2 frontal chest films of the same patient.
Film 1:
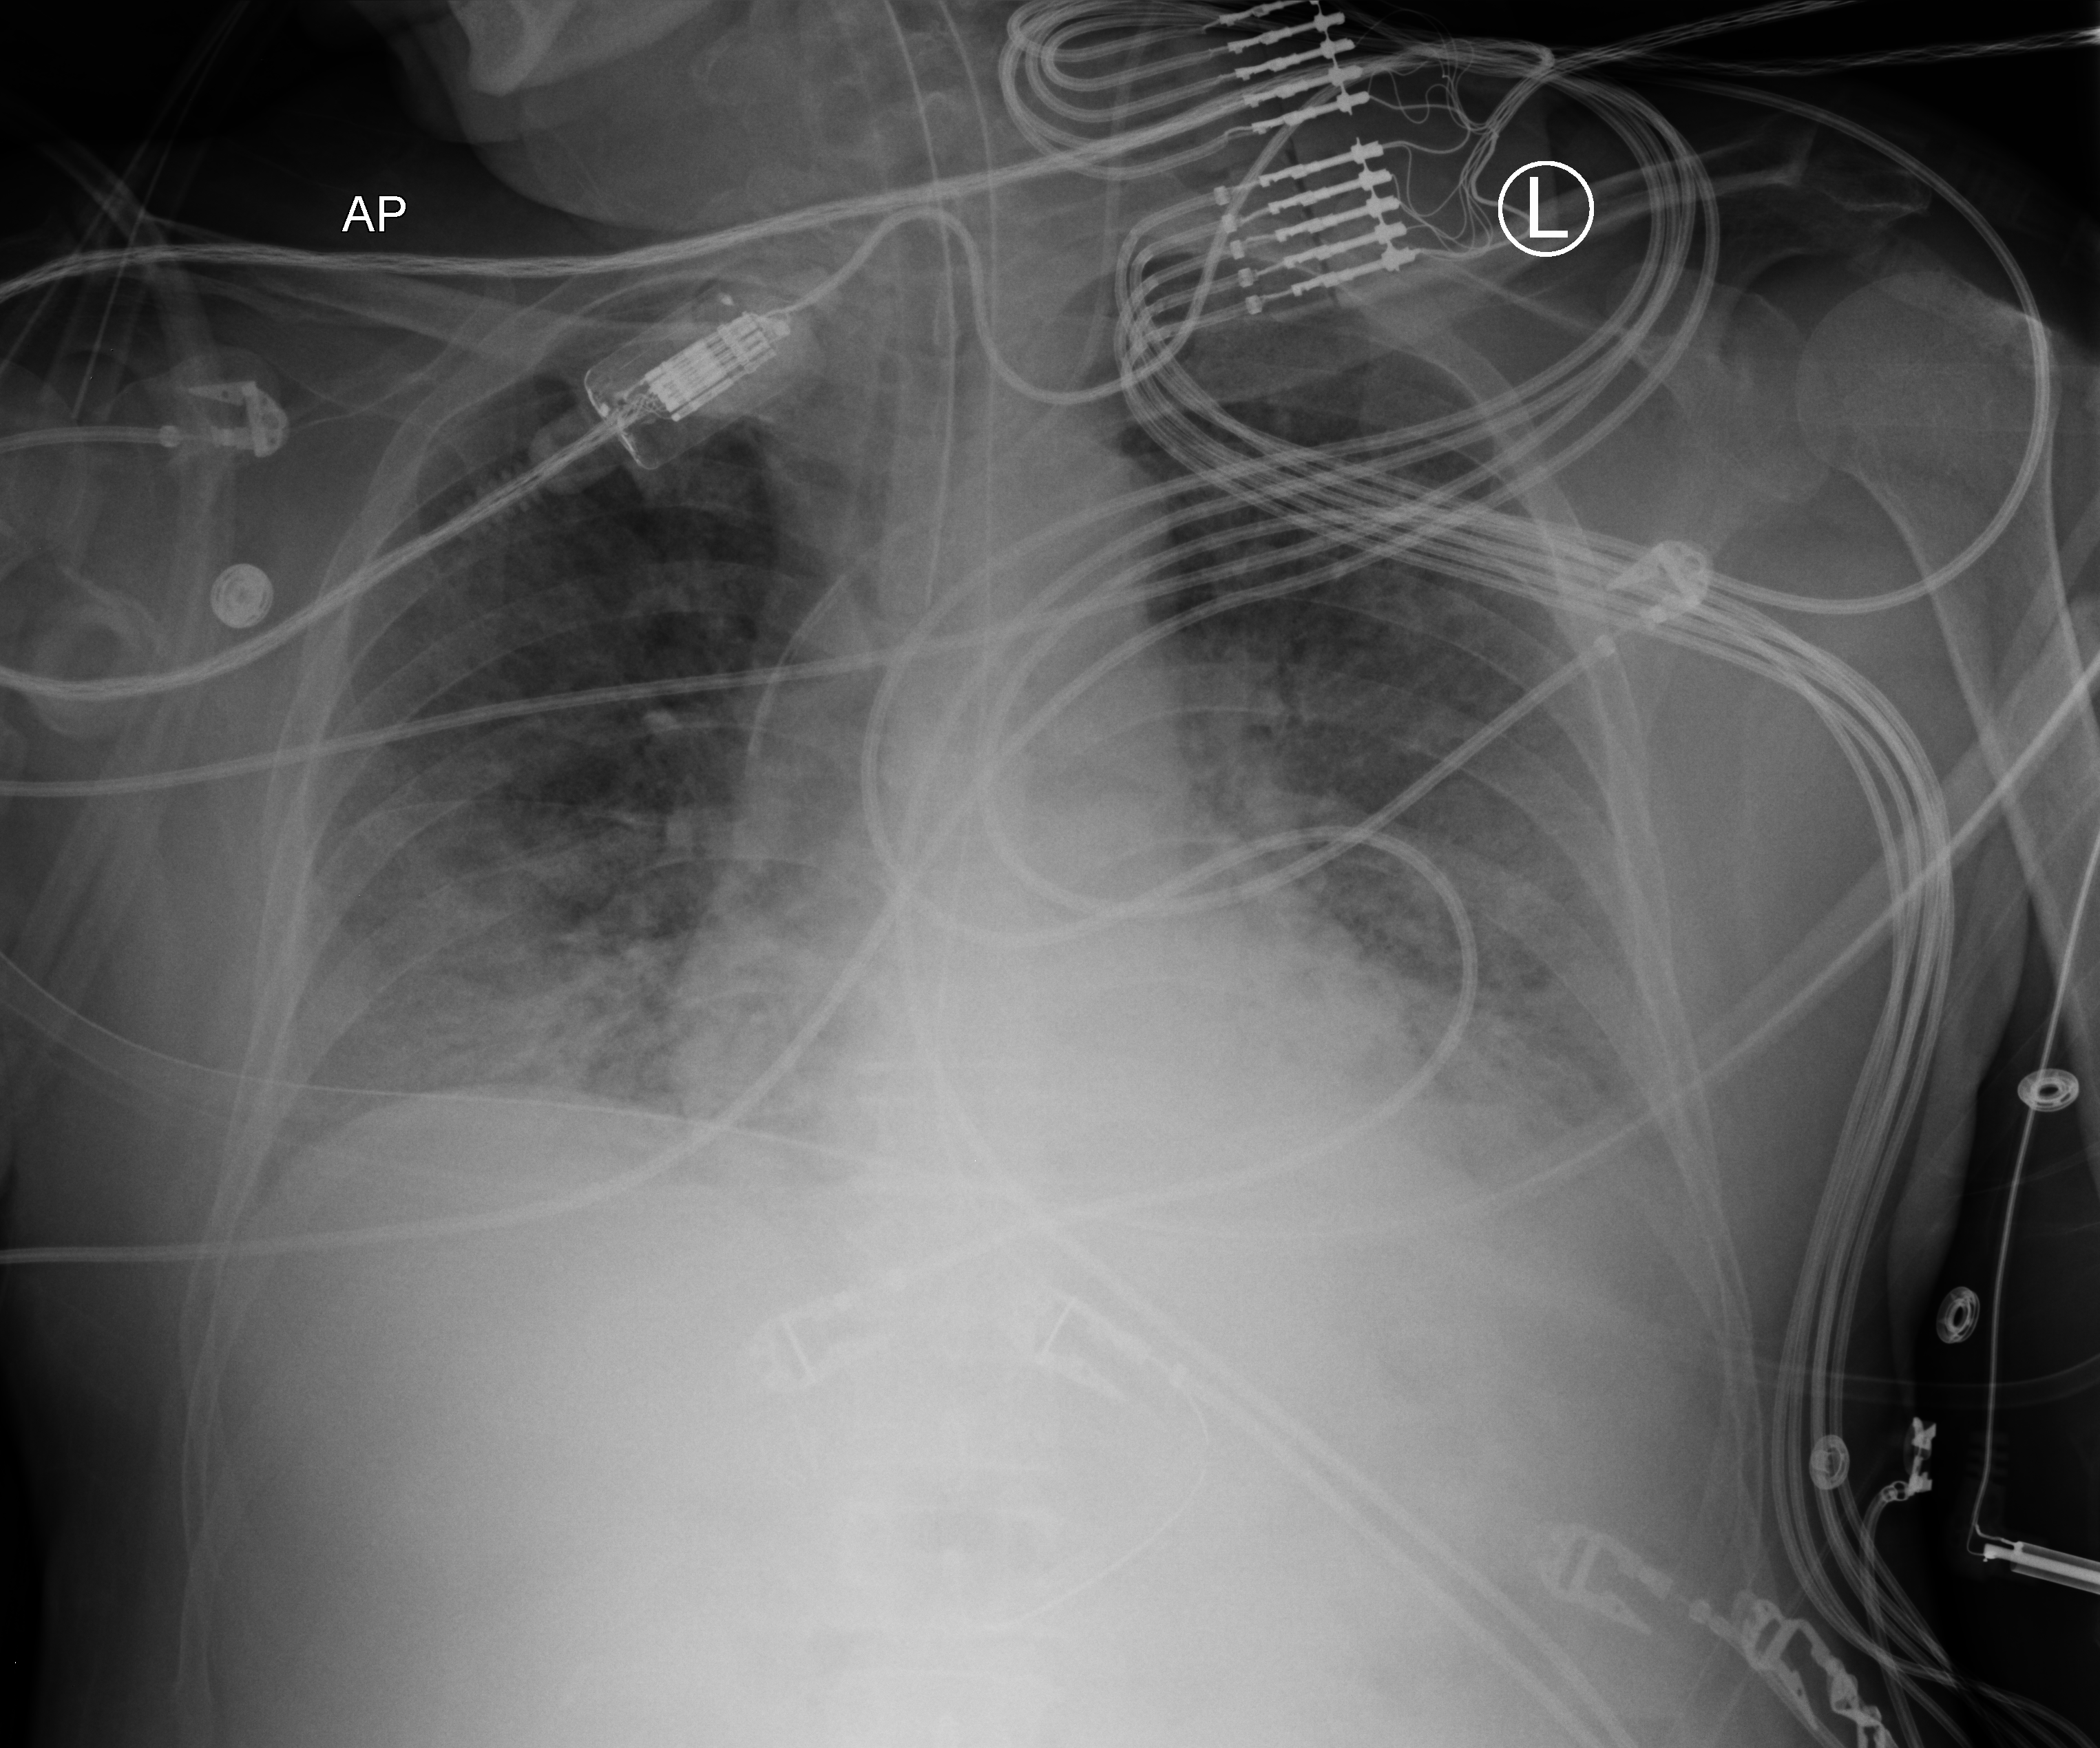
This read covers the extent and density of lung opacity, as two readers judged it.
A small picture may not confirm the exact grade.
Right lung: one reader saw mixed opacity, mostly ground-glass, involving 51–75%; the other saw ground-glass opacity, involving 25–50%. Left lung: one reader saw mixed opacity, mostly ground-glass, involving 51–75%; the other saw ground-glass opacity, involving 25–50%.
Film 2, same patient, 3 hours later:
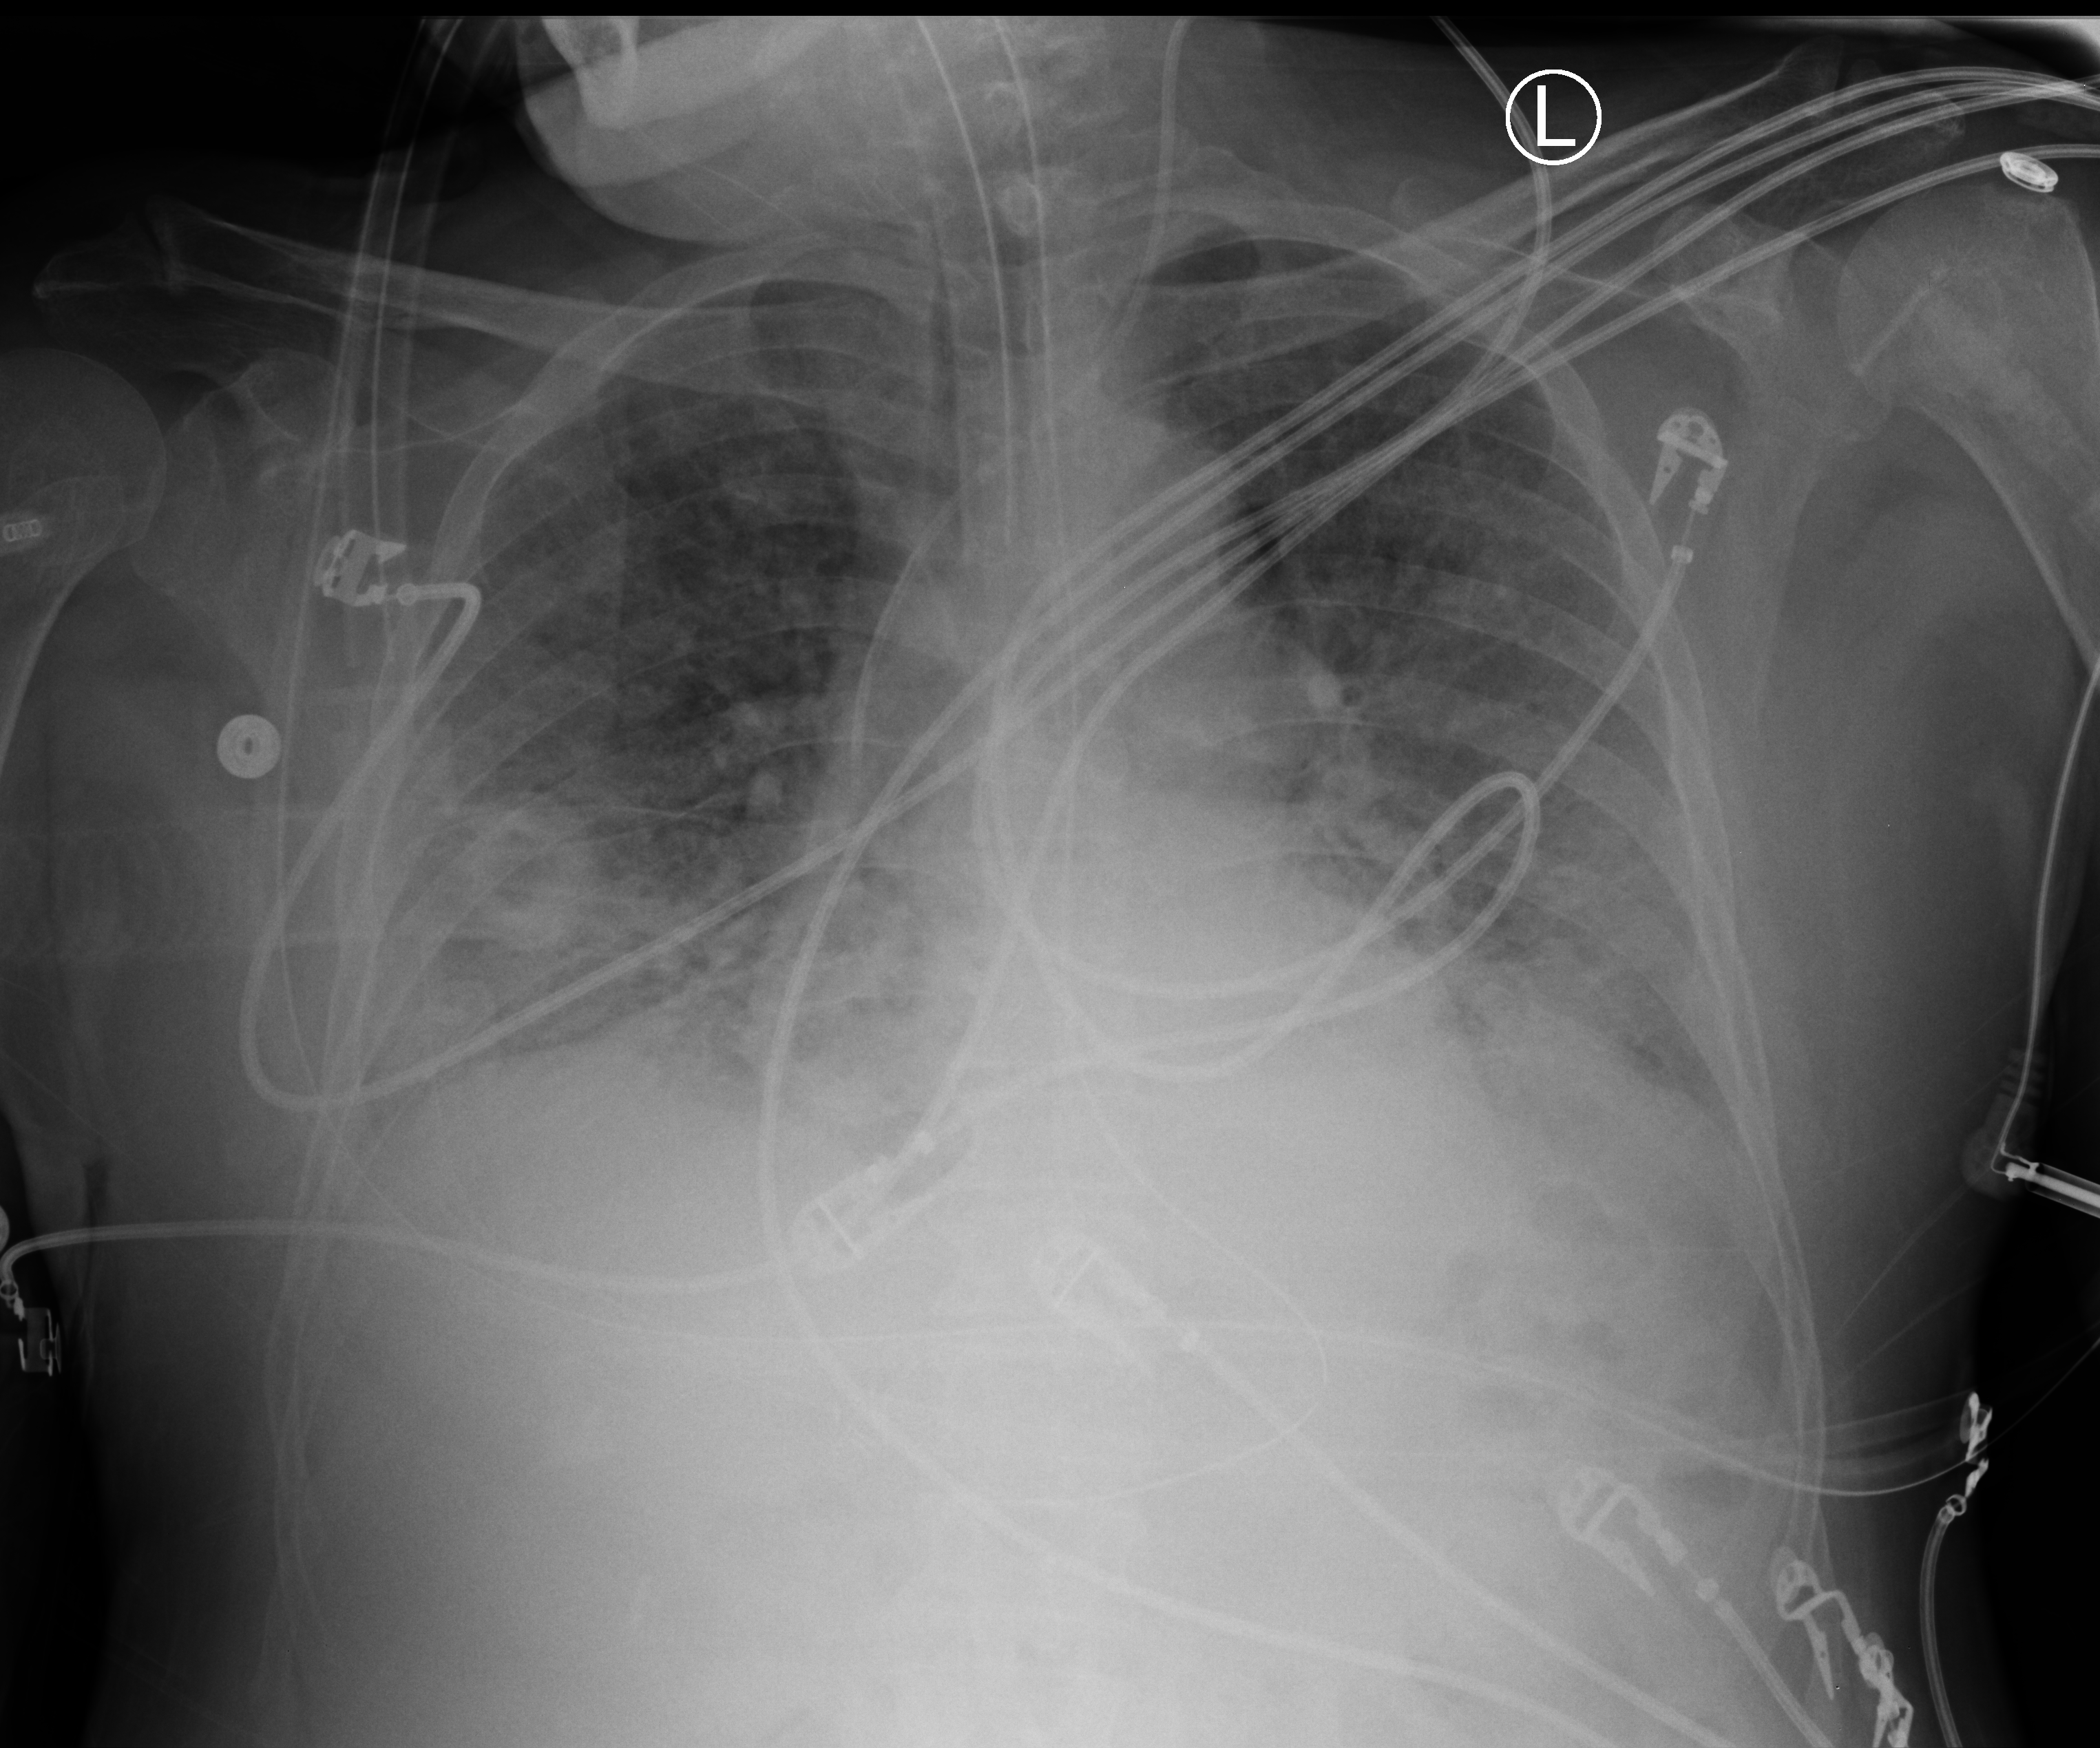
Right lung: ground-glass opacity, involving 25–75% (readers differ). Left lung: ground-glass opacity, involving 25–75% (readers differ).
The first and last films have the same mean total extent, 5 of 8.